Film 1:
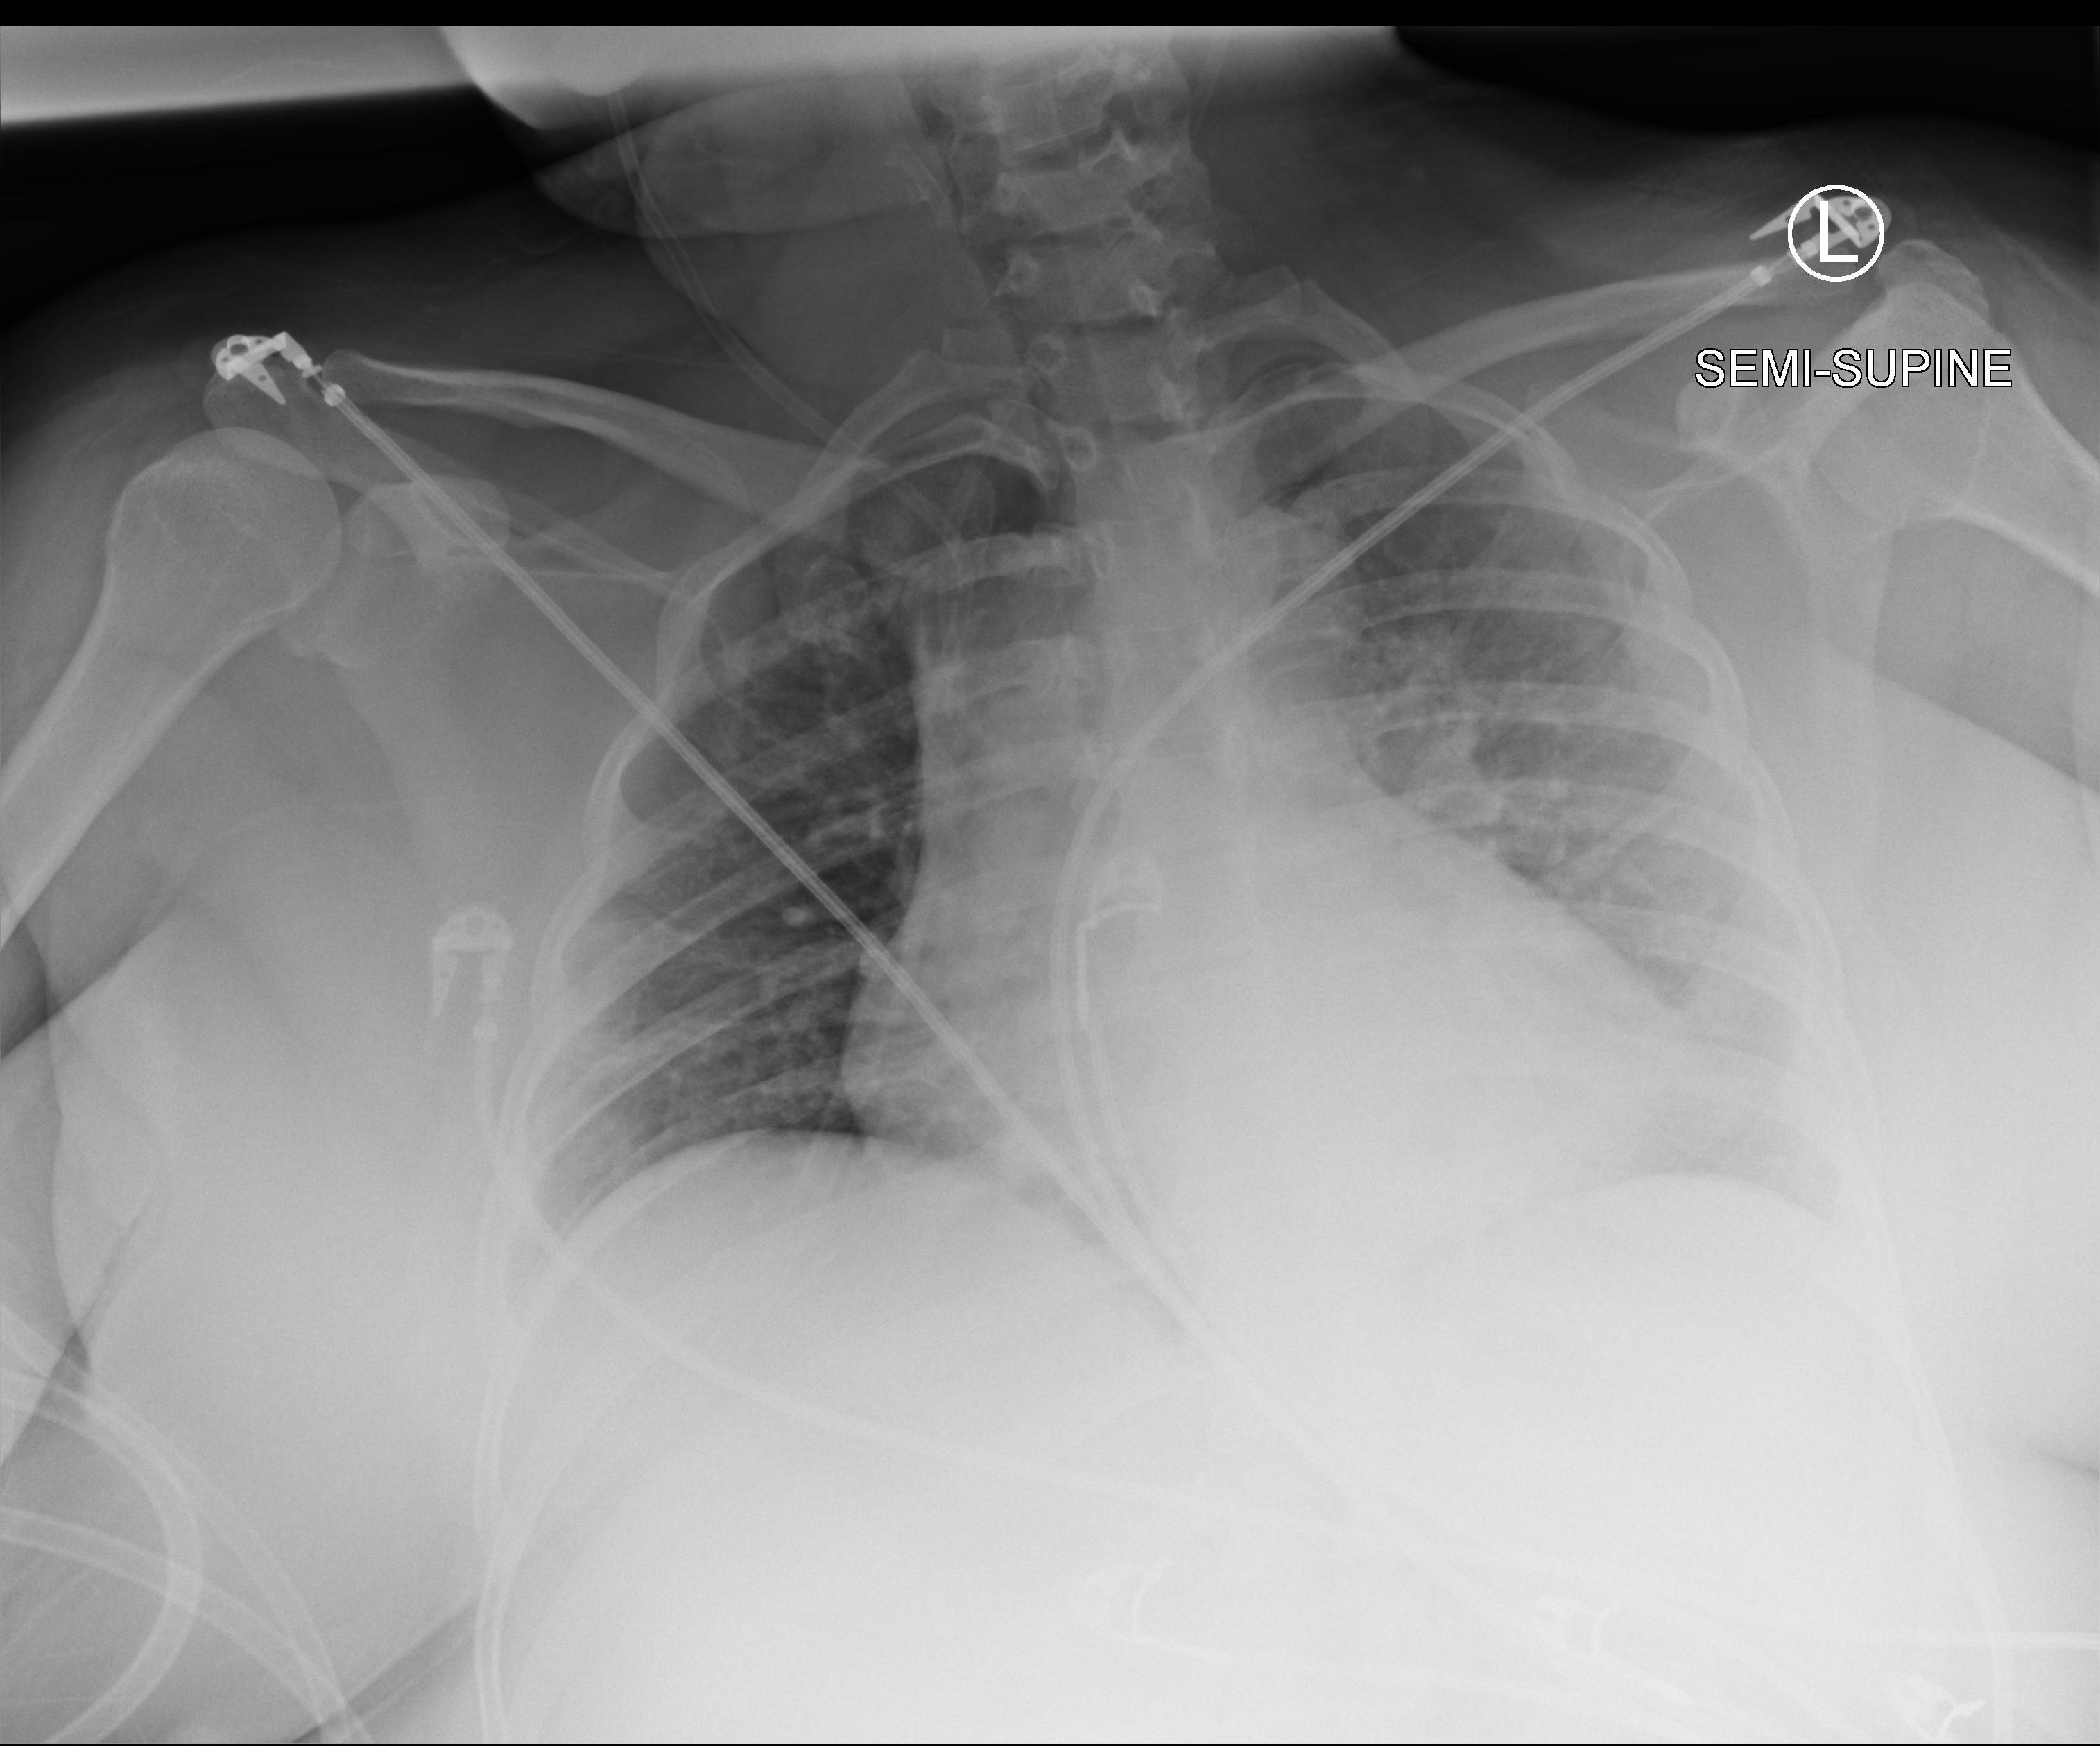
Frontal chest radiograph.
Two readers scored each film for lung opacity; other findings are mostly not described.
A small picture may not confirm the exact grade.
Right lung: clear. Left lung: clear to one reader; ground-glass opacity involving under 25% to the other.
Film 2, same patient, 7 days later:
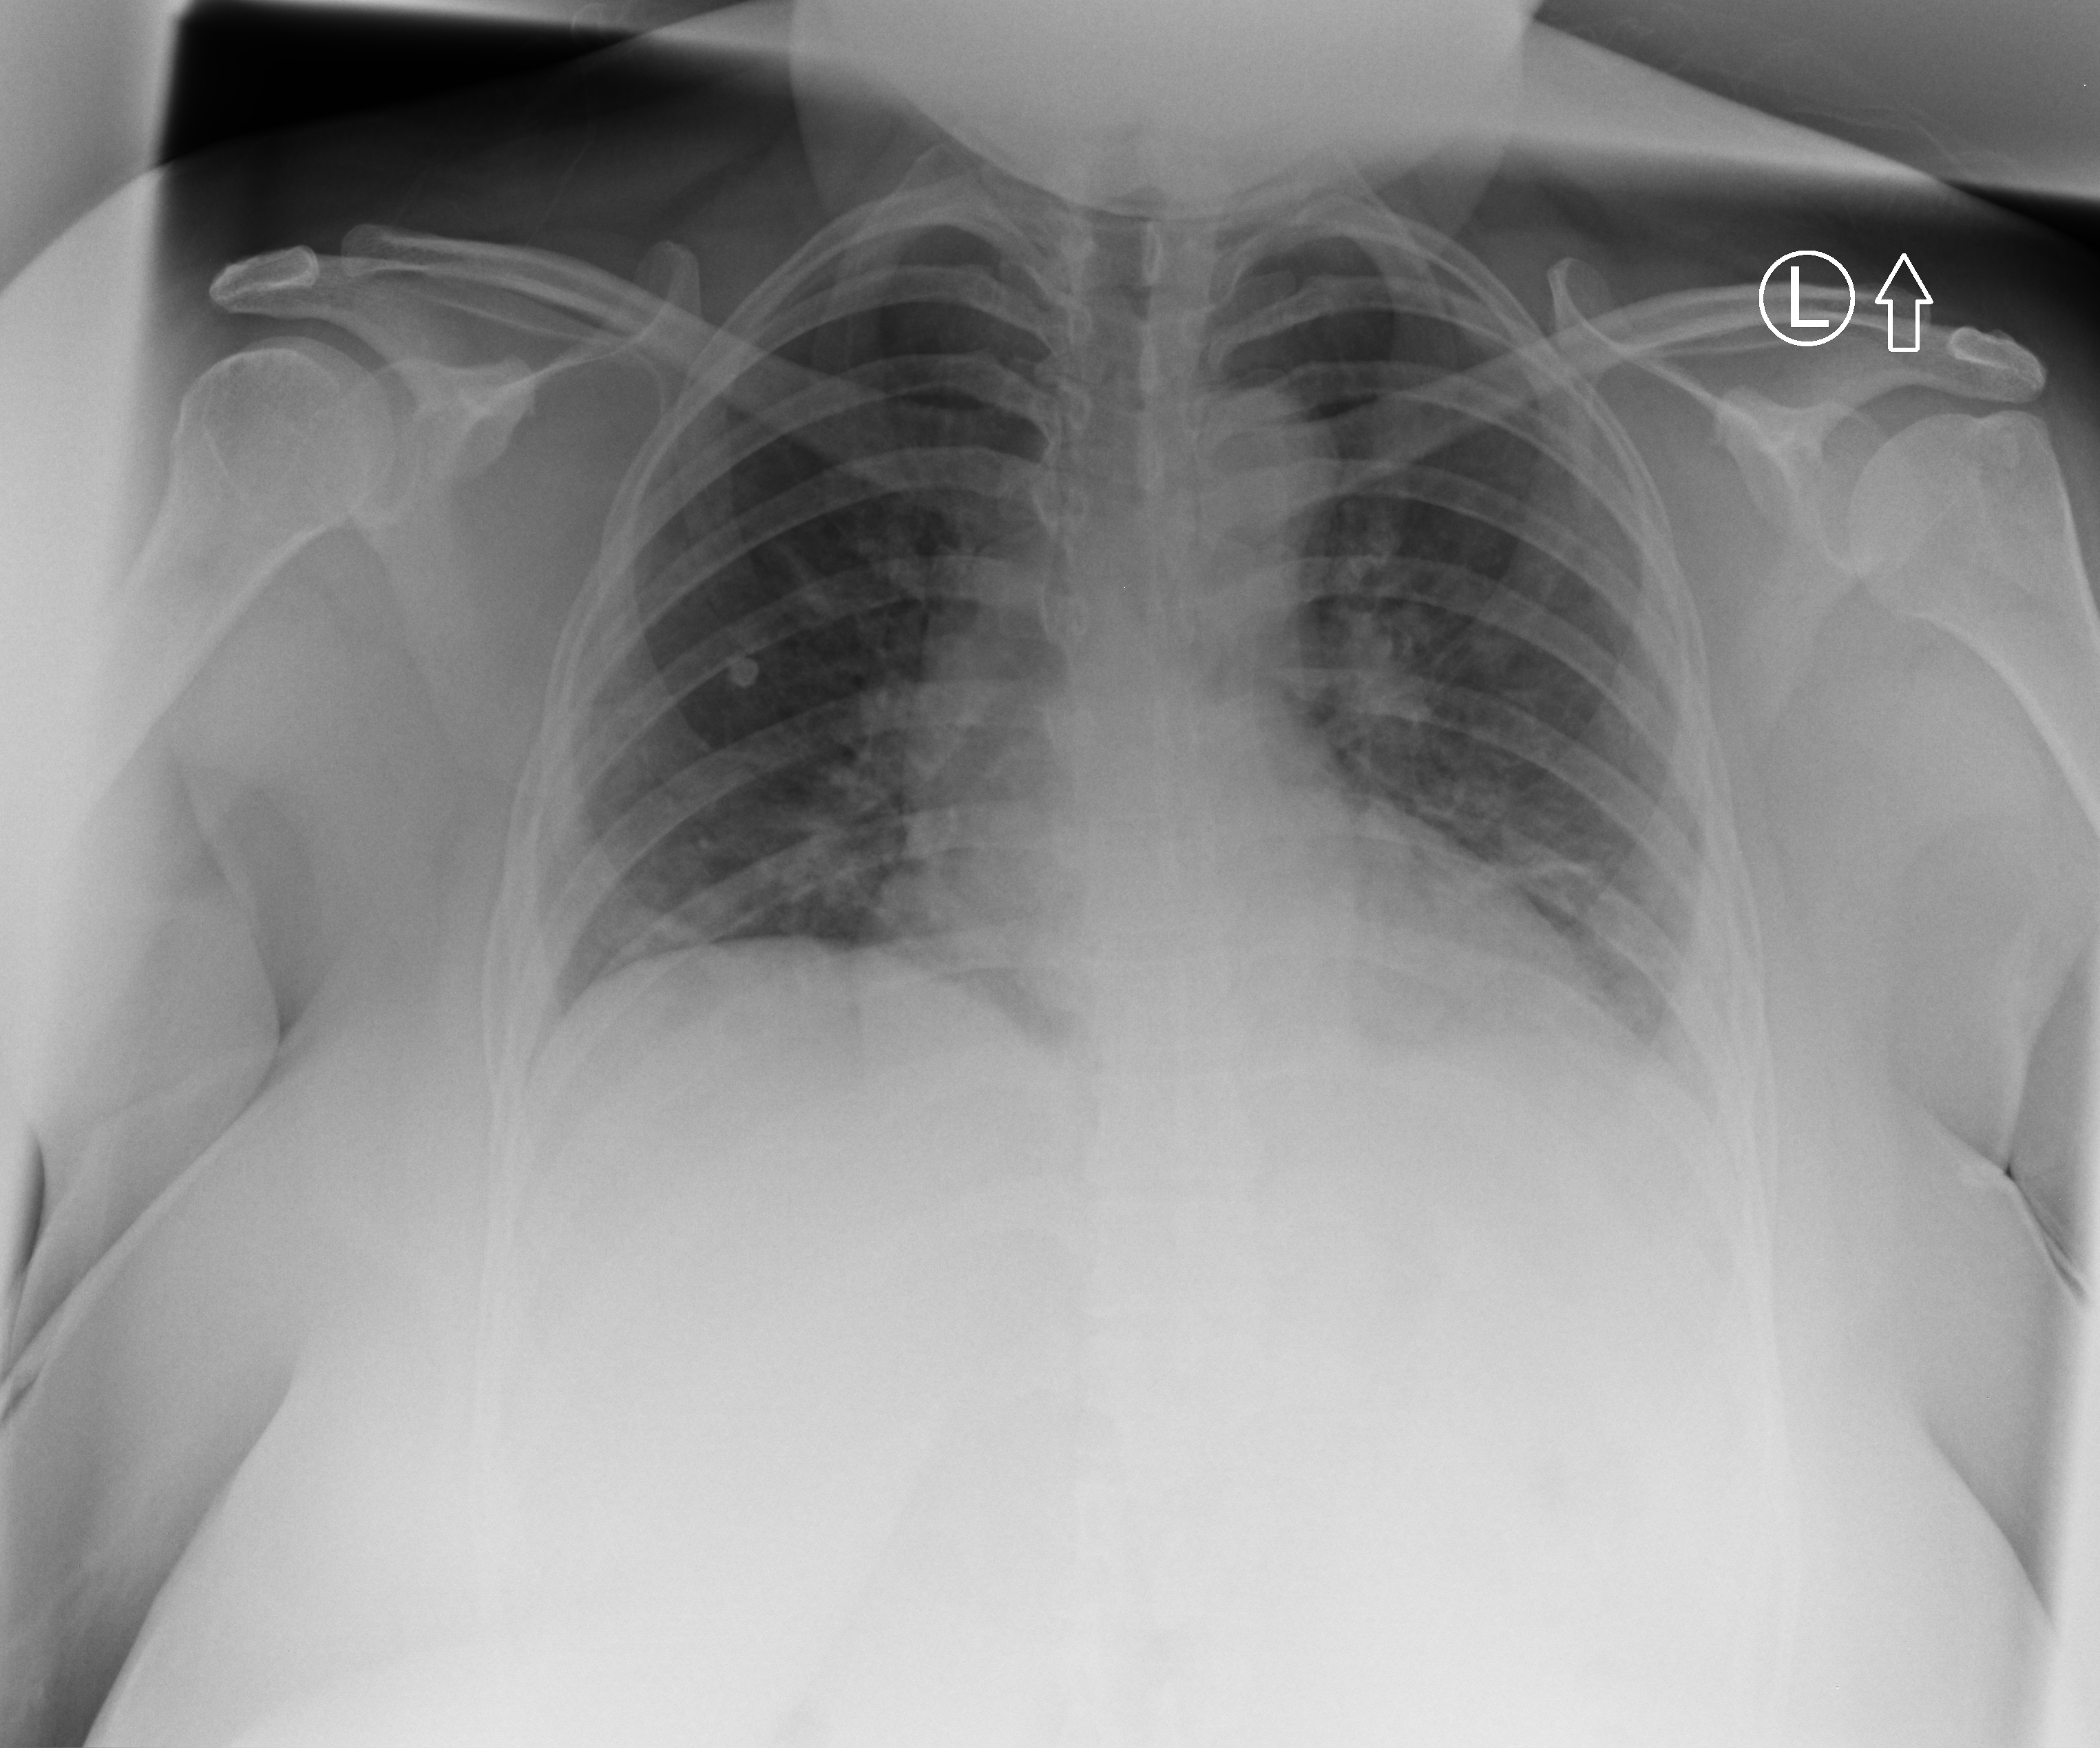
Right lung: clear to one reader; mixed opacity, mostly ground-glass involving under 25% to the other. Left lung: mixed opacity, mostly ground-glass, involving under 25%.
Mean total extent rose from 0.5 of 8 on the first film to 1.5 on the last.